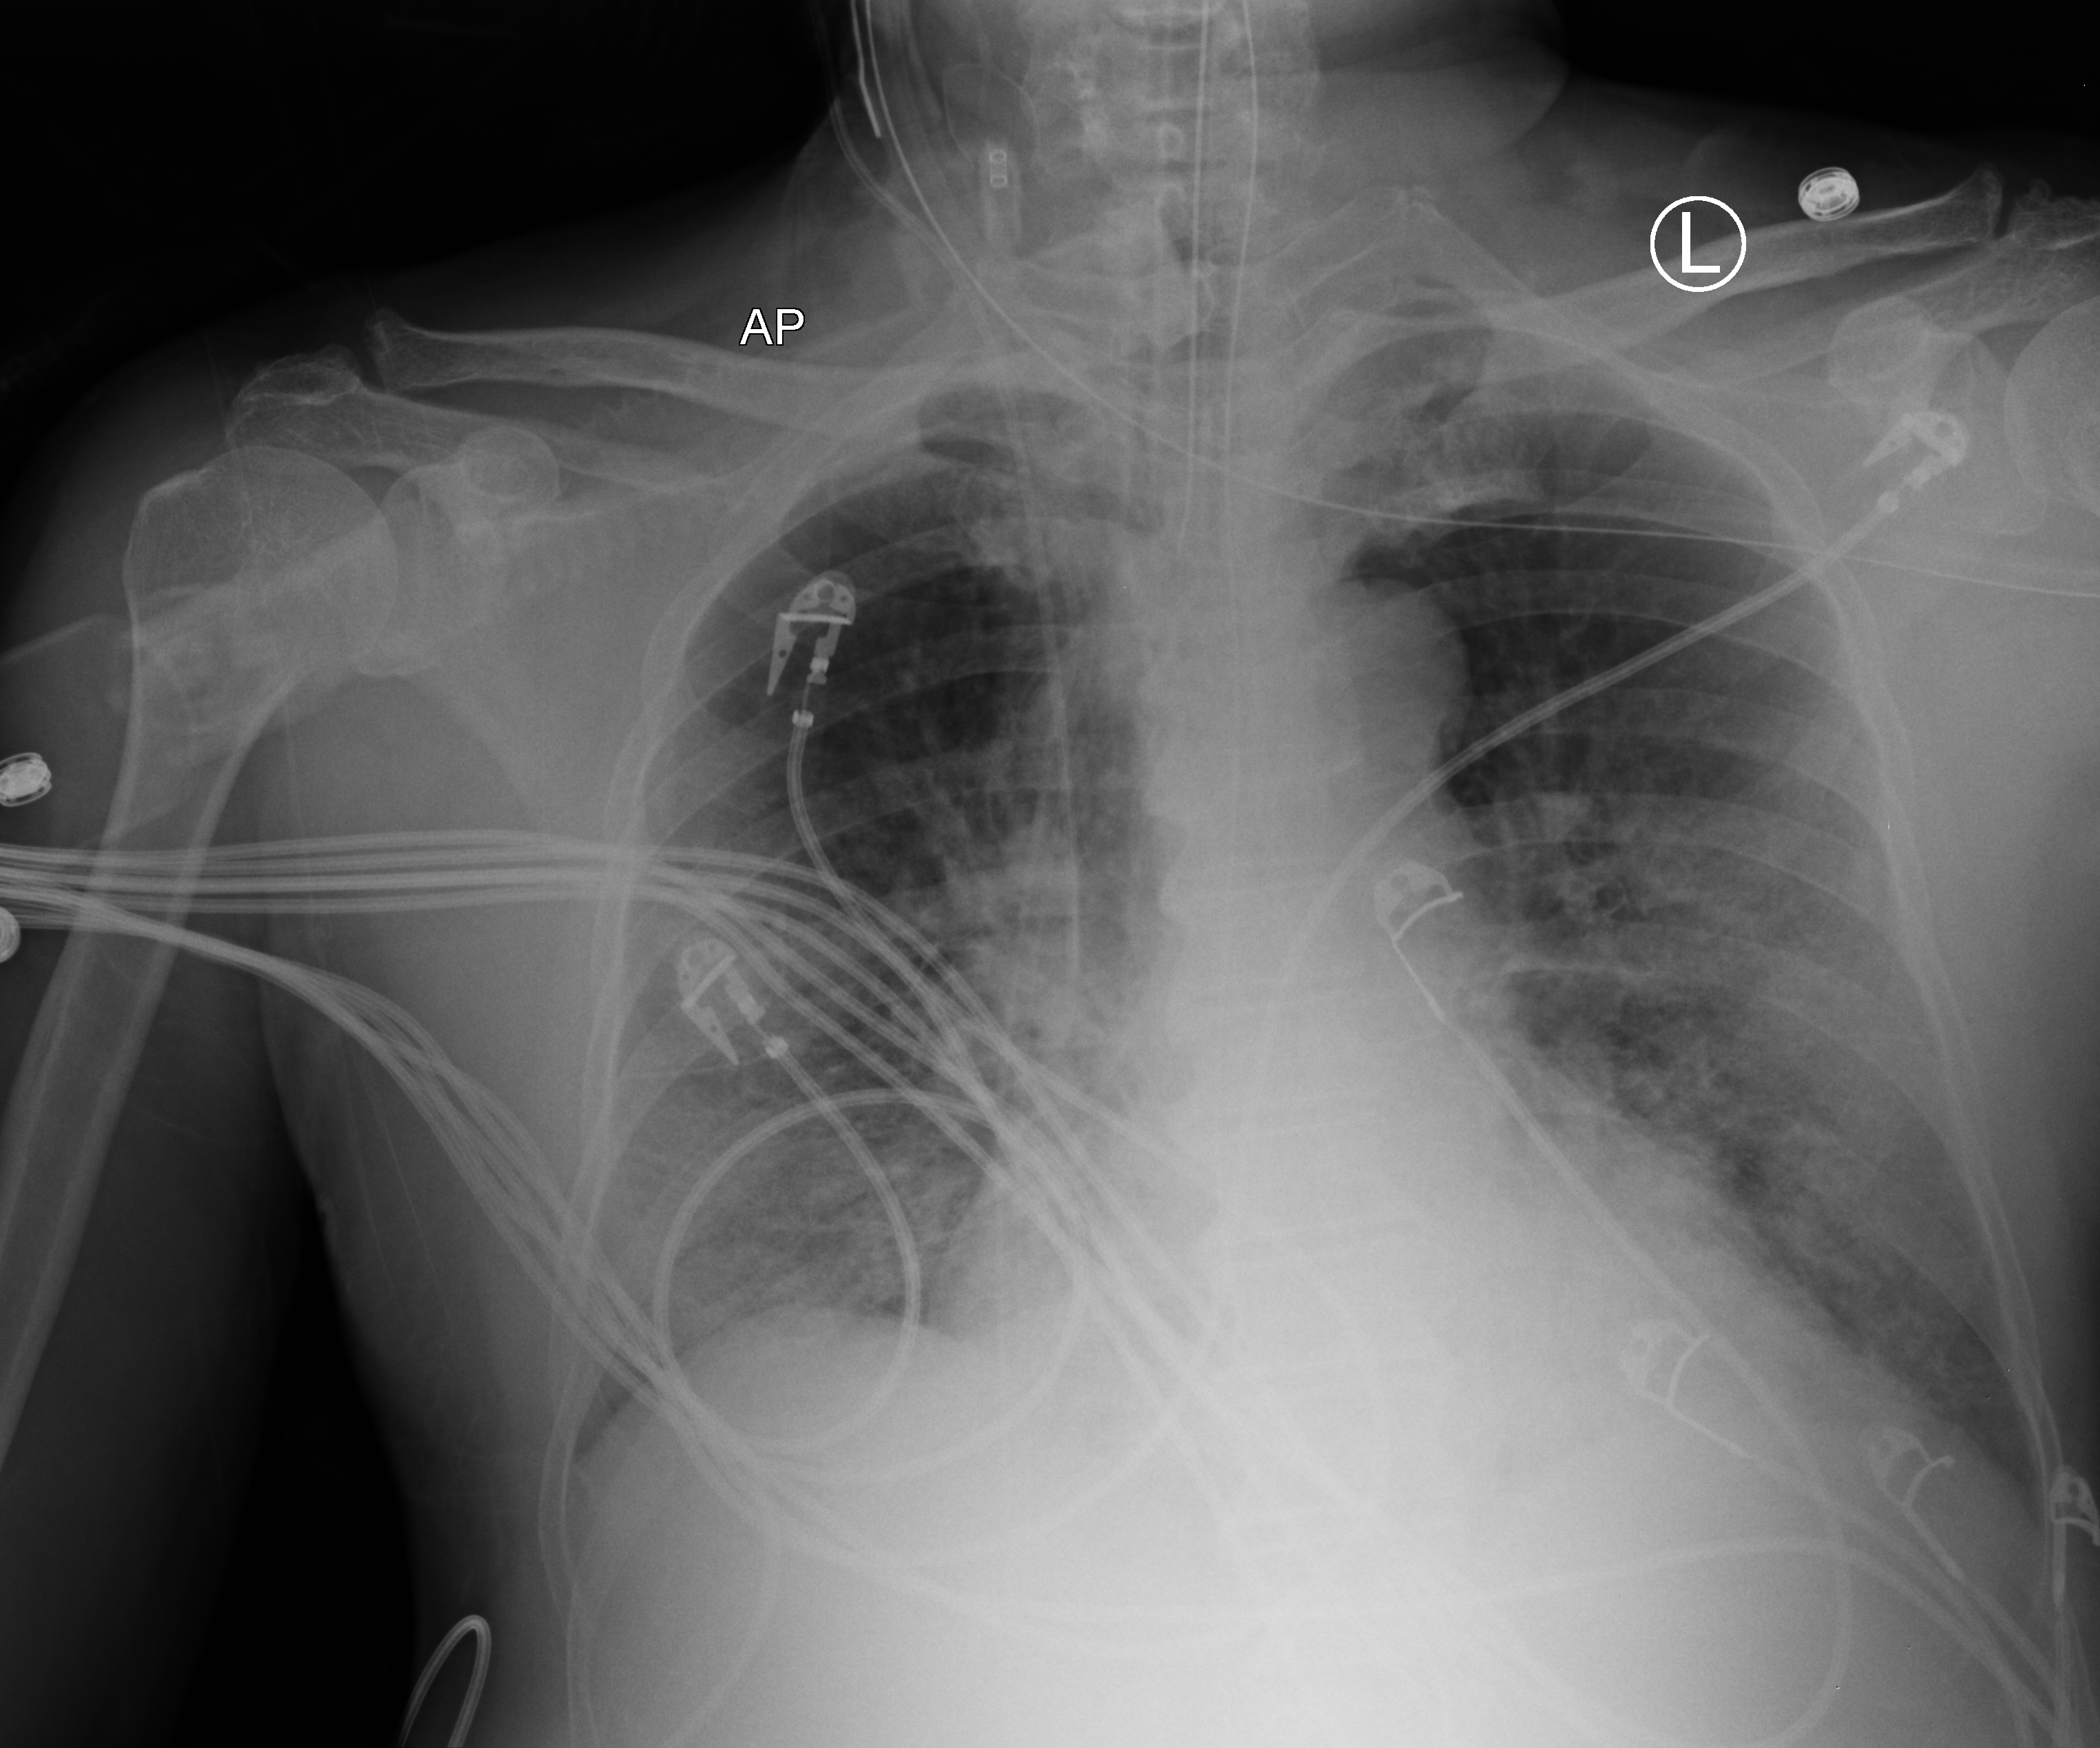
Frontal chest film.
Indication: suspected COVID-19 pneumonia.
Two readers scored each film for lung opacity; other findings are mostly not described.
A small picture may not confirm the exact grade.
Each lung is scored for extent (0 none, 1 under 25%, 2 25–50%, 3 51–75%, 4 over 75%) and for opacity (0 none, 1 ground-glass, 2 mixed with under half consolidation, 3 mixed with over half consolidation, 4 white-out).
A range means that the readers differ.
Right lung extent 3, opacity 2; left lung extent 3, opacity 2. Mean totals: extent 6 of 8, opacity 4 of 8.